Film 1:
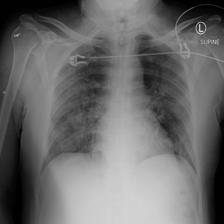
Chest X-ray, frontal view.
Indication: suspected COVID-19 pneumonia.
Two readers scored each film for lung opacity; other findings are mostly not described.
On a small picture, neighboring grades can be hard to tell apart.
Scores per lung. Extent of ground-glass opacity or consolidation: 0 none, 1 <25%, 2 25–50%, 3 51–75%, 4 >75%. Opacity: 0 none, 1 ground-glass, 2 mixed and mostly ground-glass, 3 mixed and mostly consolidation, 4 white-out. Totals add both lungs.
Reader 1: extent right 3, left 2 (total 5); opacity right 3, left 3 (total 6).
Reader 2: extent right 4, left 3 (total 7); opacity right 2, left 2 (total 4).
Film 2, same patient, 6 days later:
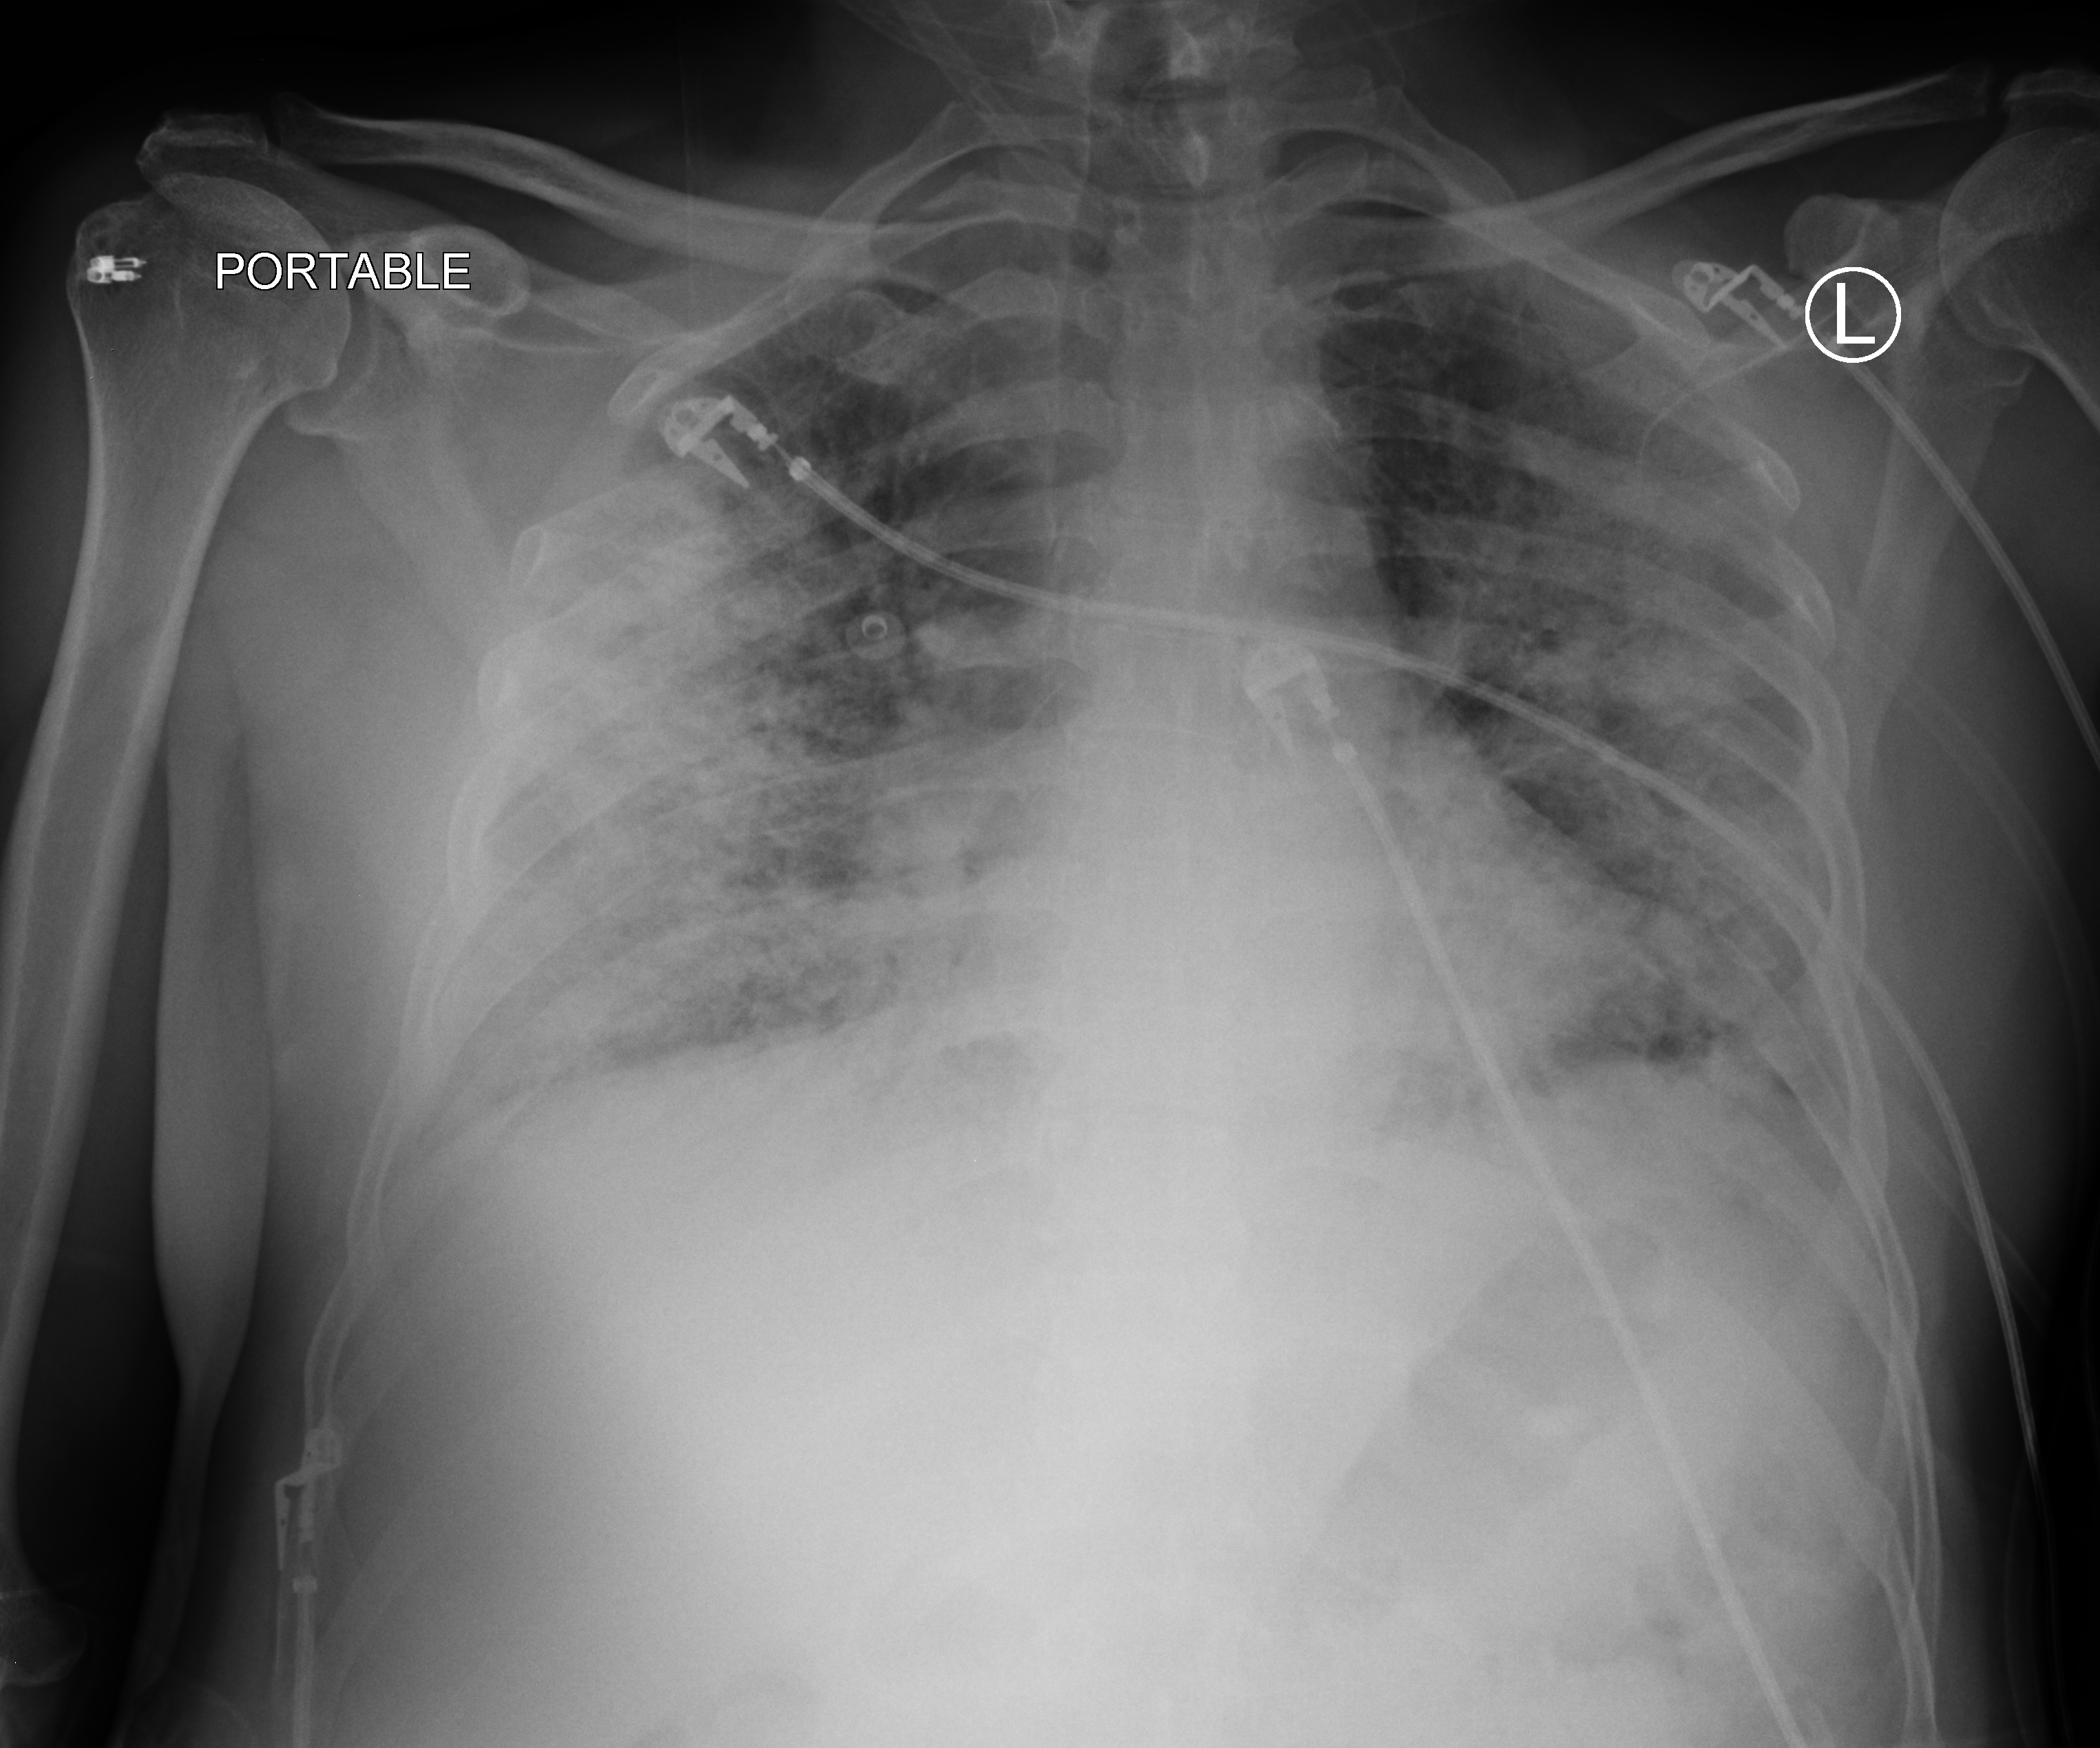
Reader 1: extent right 4, left 4 (total 8); opacity right 3, left 3 (total 6).
Reader 2: extent right 4, left 4 (total 8); opacity right 3, left 3 (total 6).
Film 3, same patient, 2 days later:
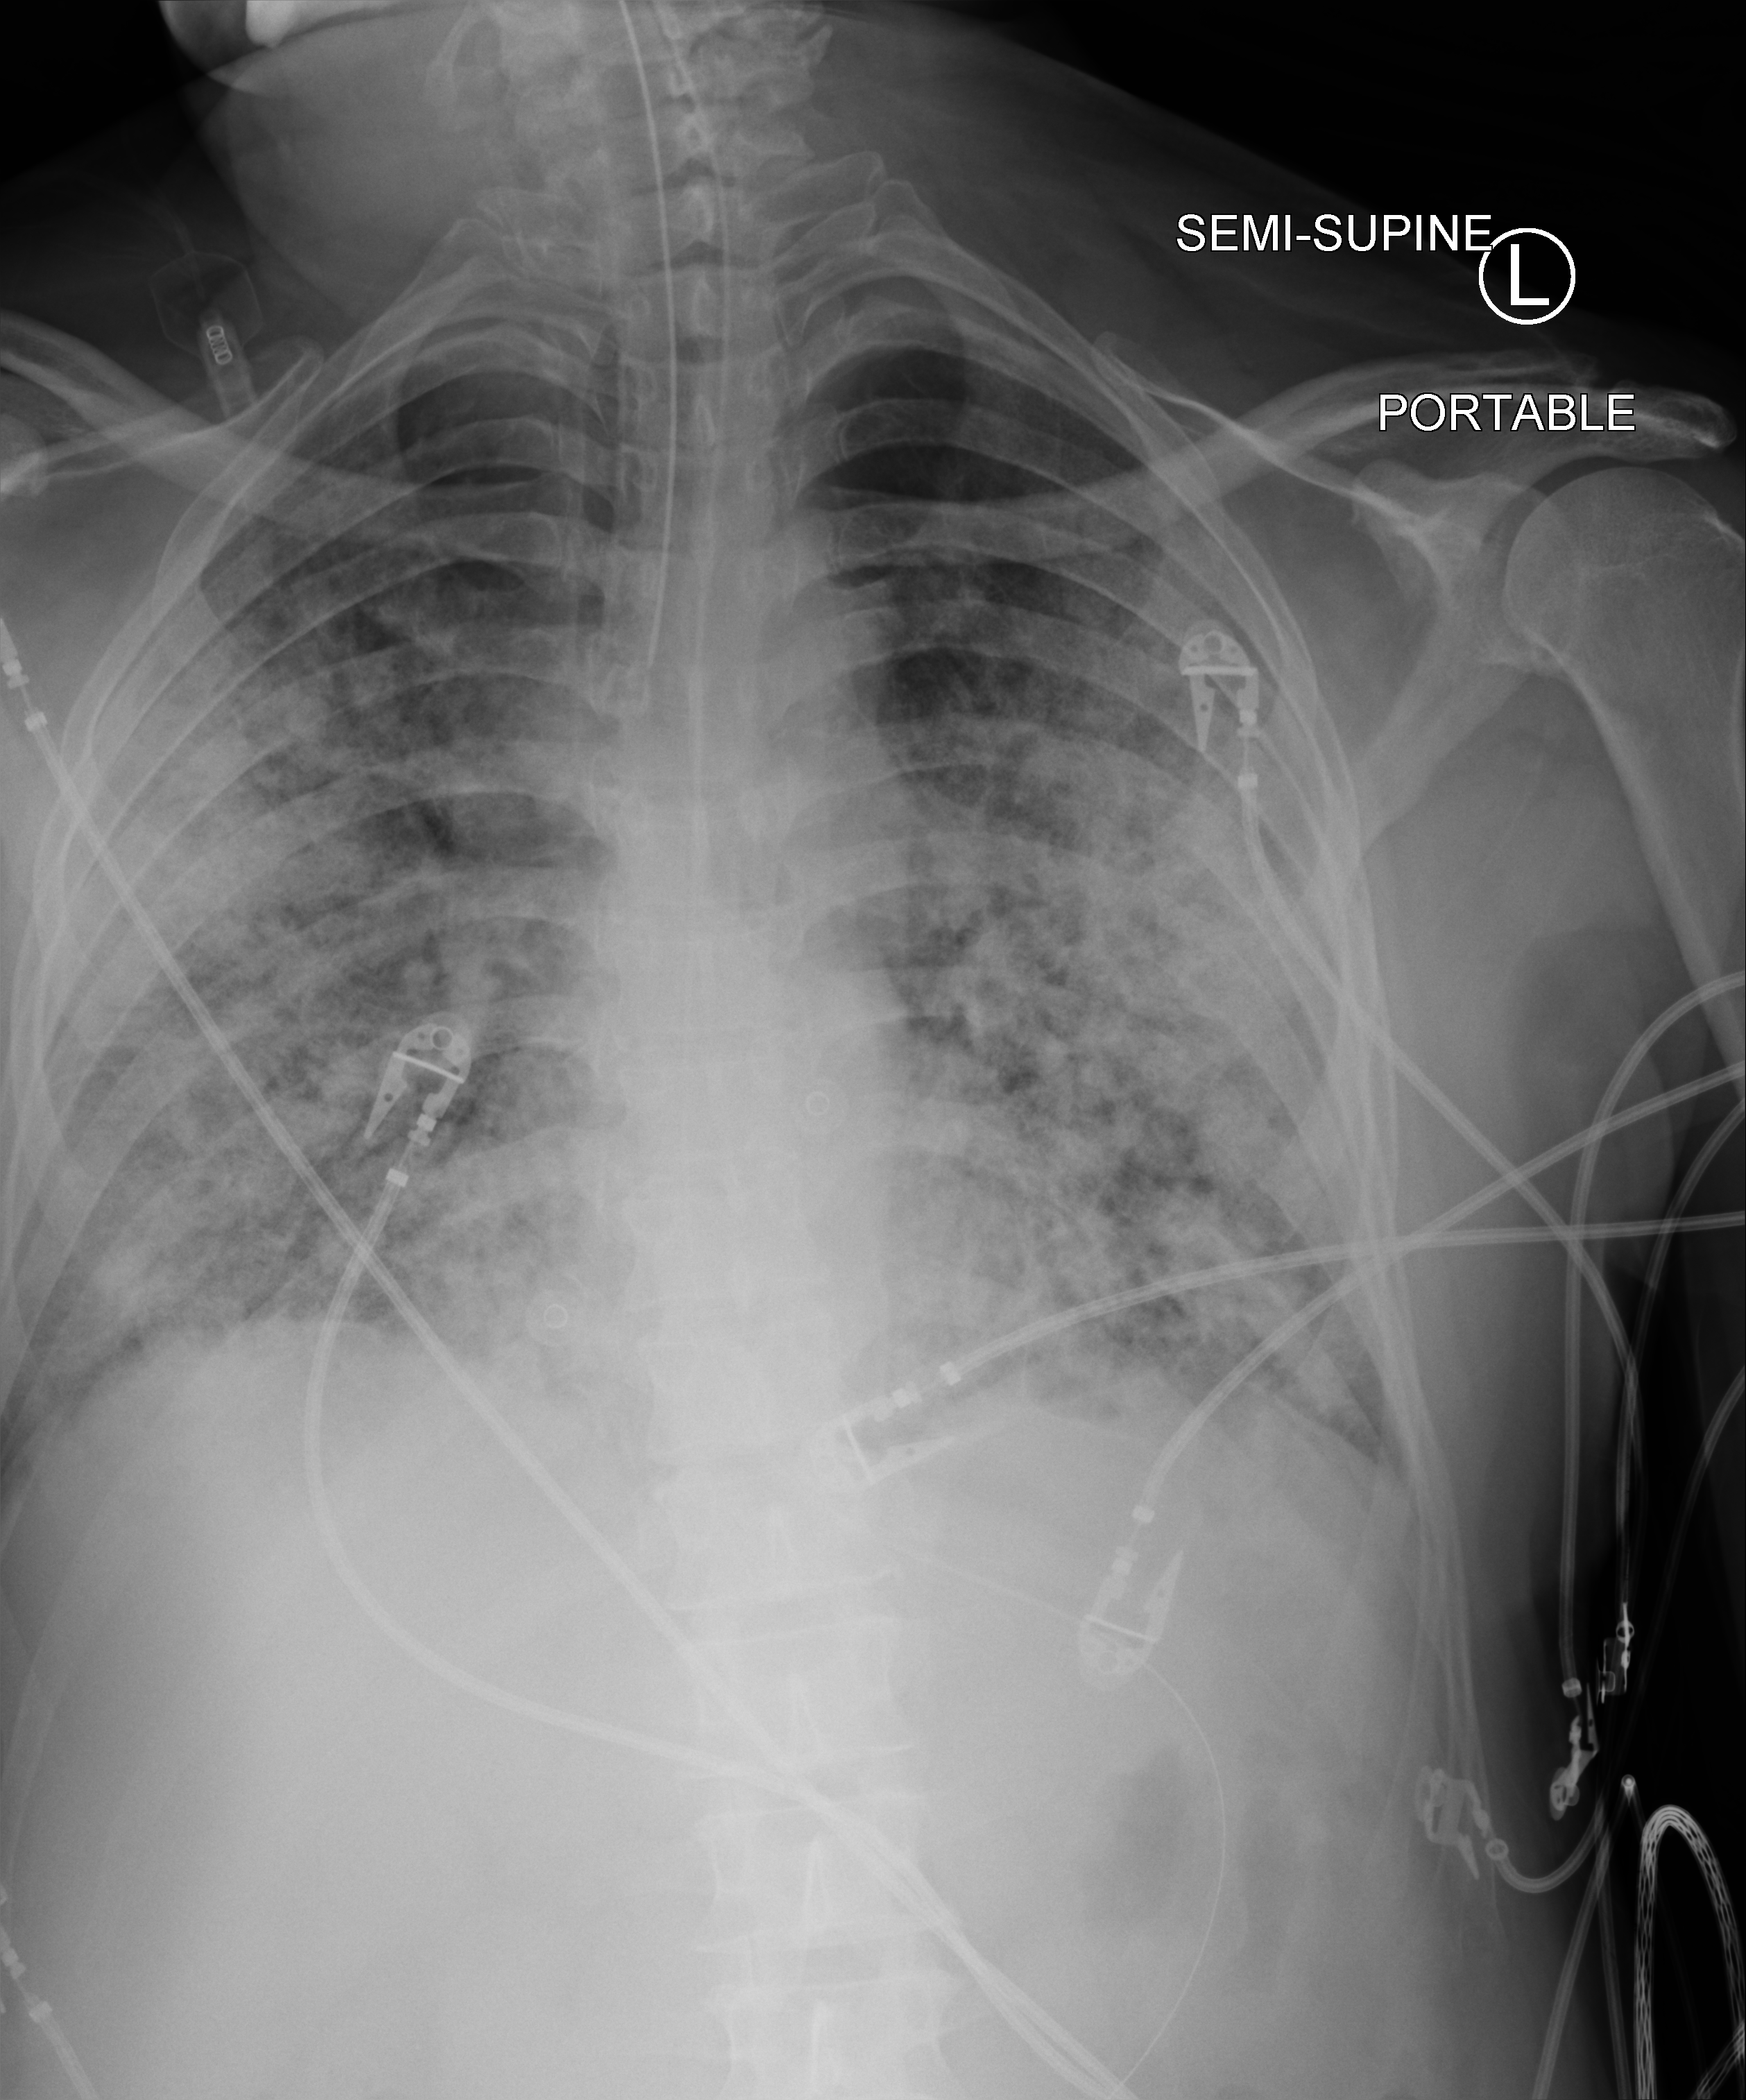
Reader 1: extent right 4, left 4 (total 8); opacity right 3, left 3 (total 6).
Reader 2: extent right 4, left 4 (total 8); opacity right 3, left 3 (total 6).
Mean total extent rose from 6 of 8 on the first film to 8 on the last.